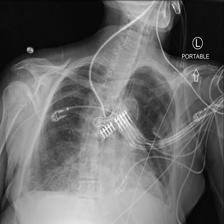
Frontal chest radiograph.
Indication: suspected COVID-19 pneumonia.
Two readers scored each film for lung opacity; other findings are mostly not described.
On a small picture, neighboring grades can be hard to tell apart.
Right lung: one reader saw mixed opacity, mostly consolidation, involving 51–75%; the other saw mixed opacity, mostly ground-glass, involving 25–50%. Left lung: one reader saw mixed opacity, mostly consolidation, involving under 25%; the other saw mixed opacity, mostly ground-glass, involving under 25%.